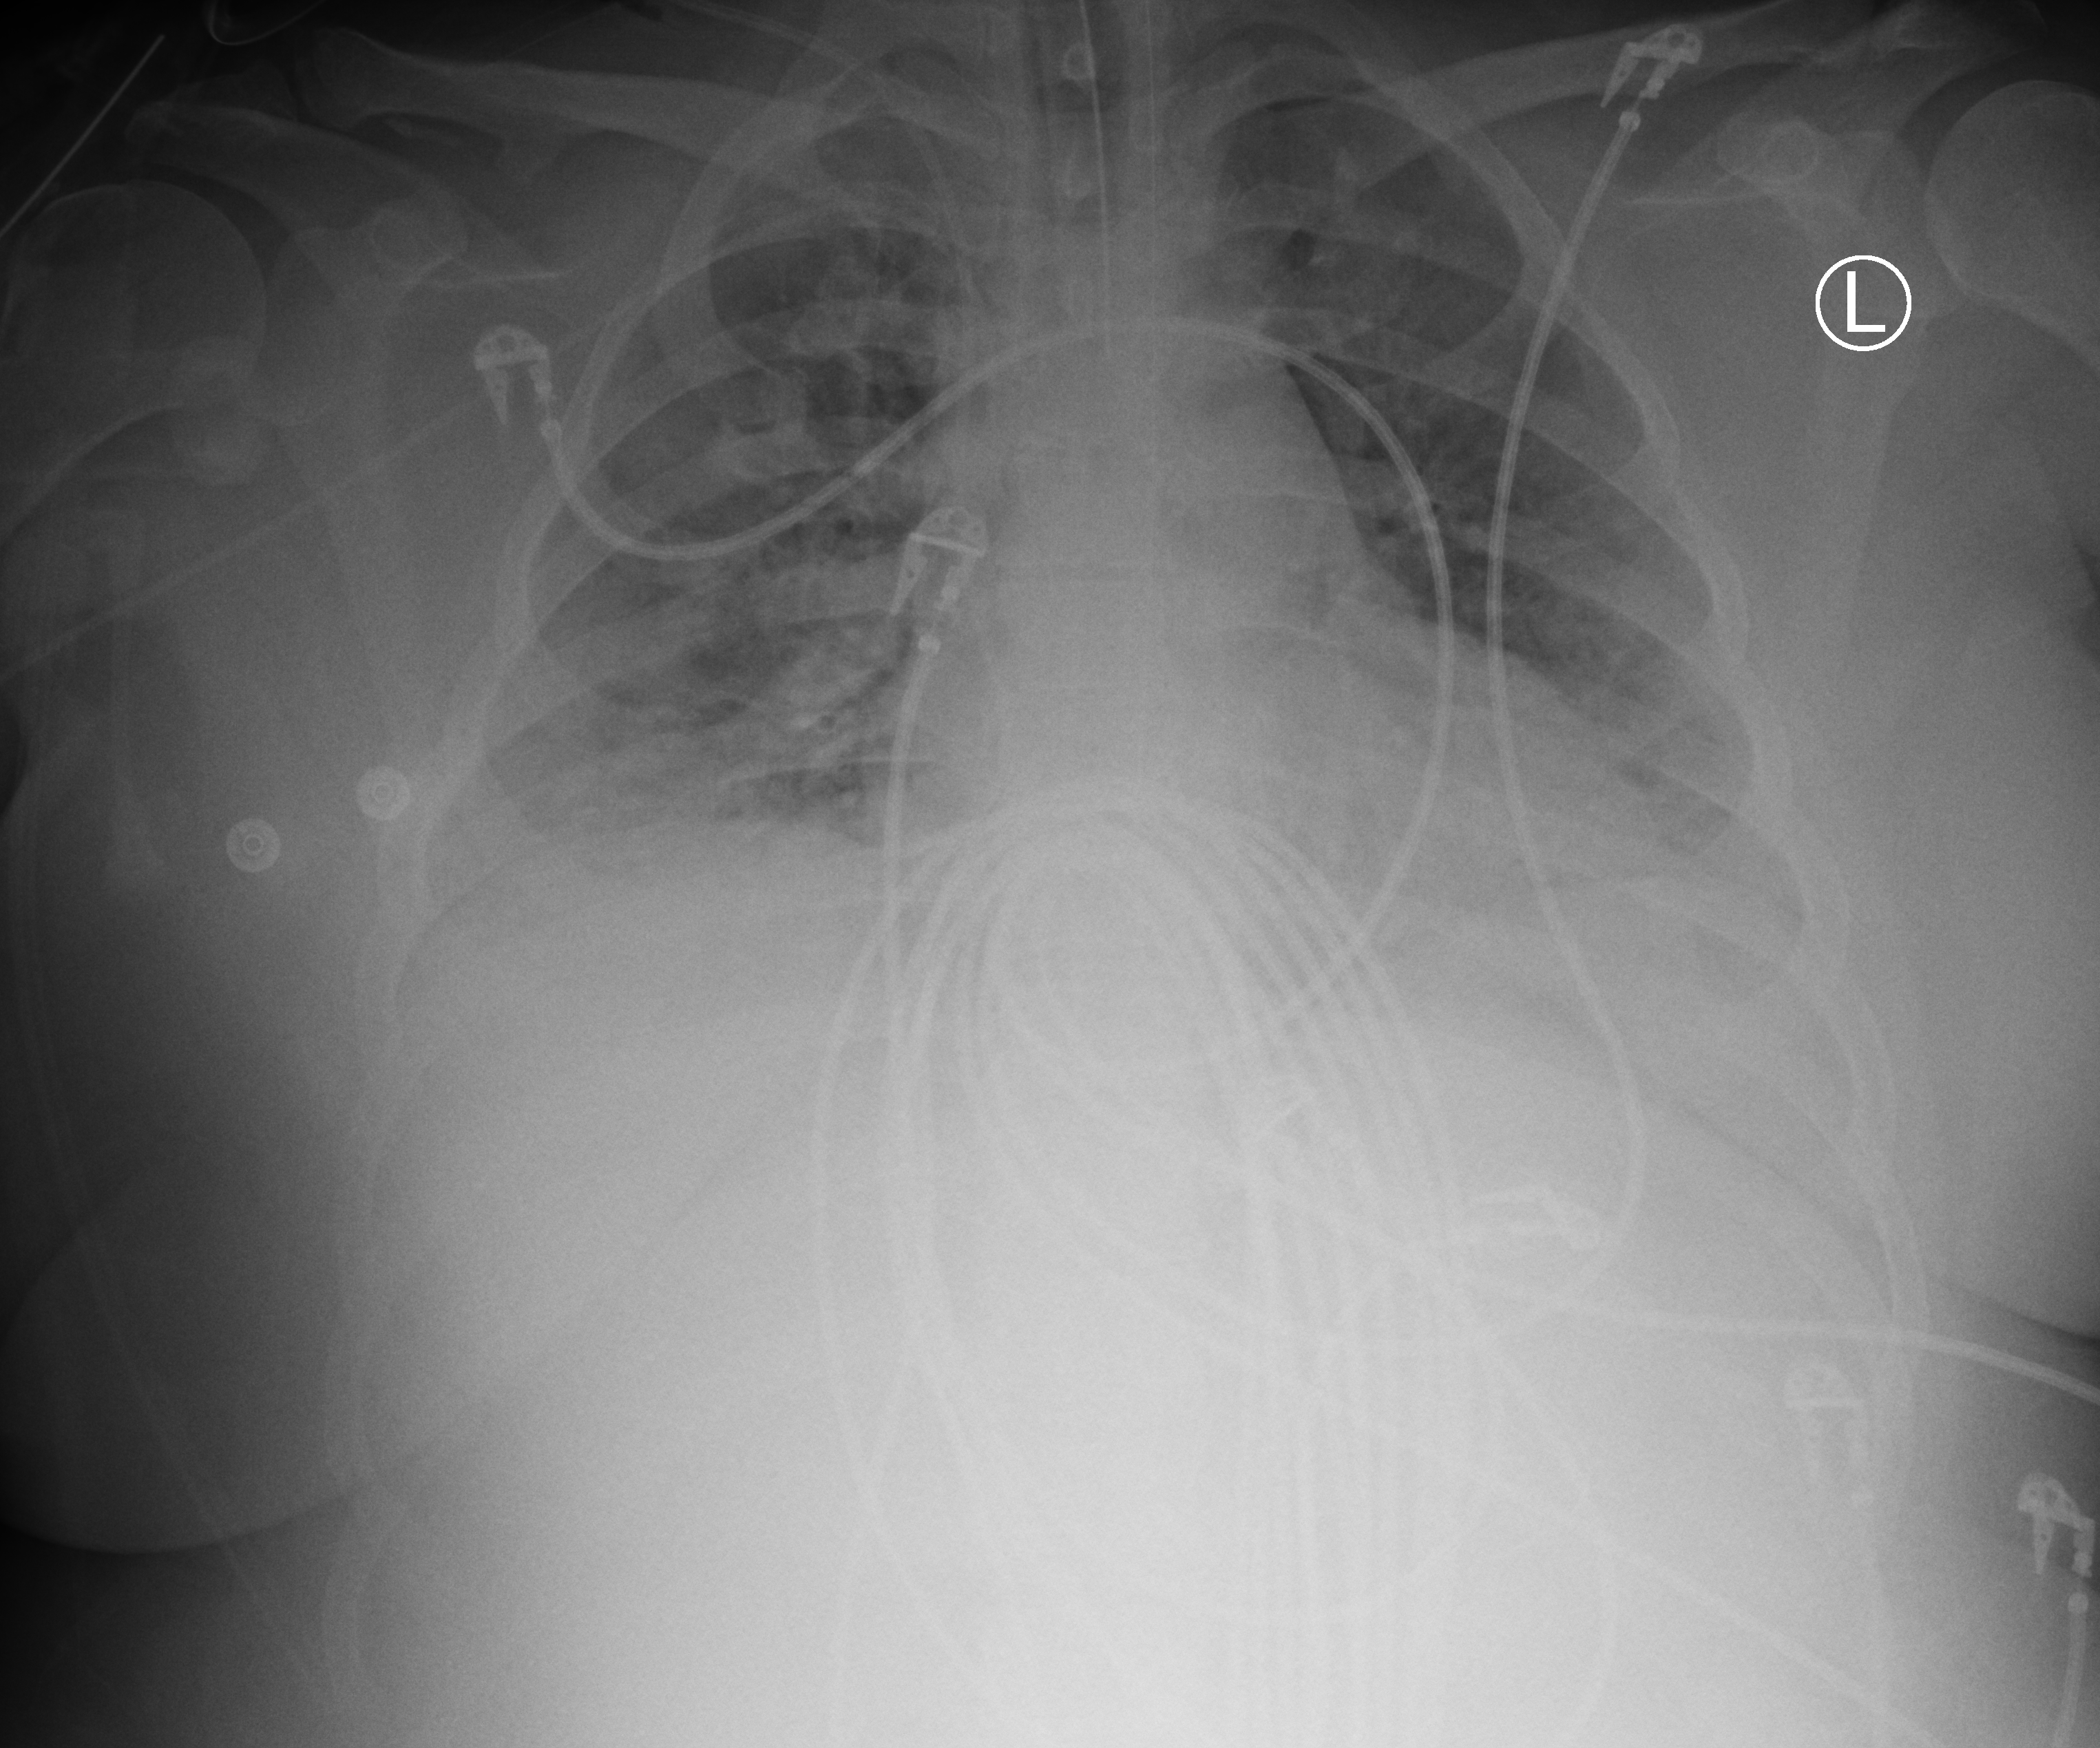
Frontal chest radiograph.
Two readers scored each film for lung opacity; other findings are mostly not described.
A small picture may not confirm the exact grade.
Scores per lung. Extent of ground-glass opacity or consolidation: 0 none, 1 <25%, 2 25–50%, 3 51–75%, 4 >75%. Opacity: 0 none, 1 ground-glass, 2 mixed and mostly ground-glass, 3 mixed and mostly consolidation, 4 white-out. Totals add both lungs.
{"reads": [{"right_extent": 3, "right_opacity": 1, "left_extent": 1, "left_opacity": 1}, {"right_extent": 4, "right_opacity": 1, "left_extent": 2, "left_opacity": 1}]}